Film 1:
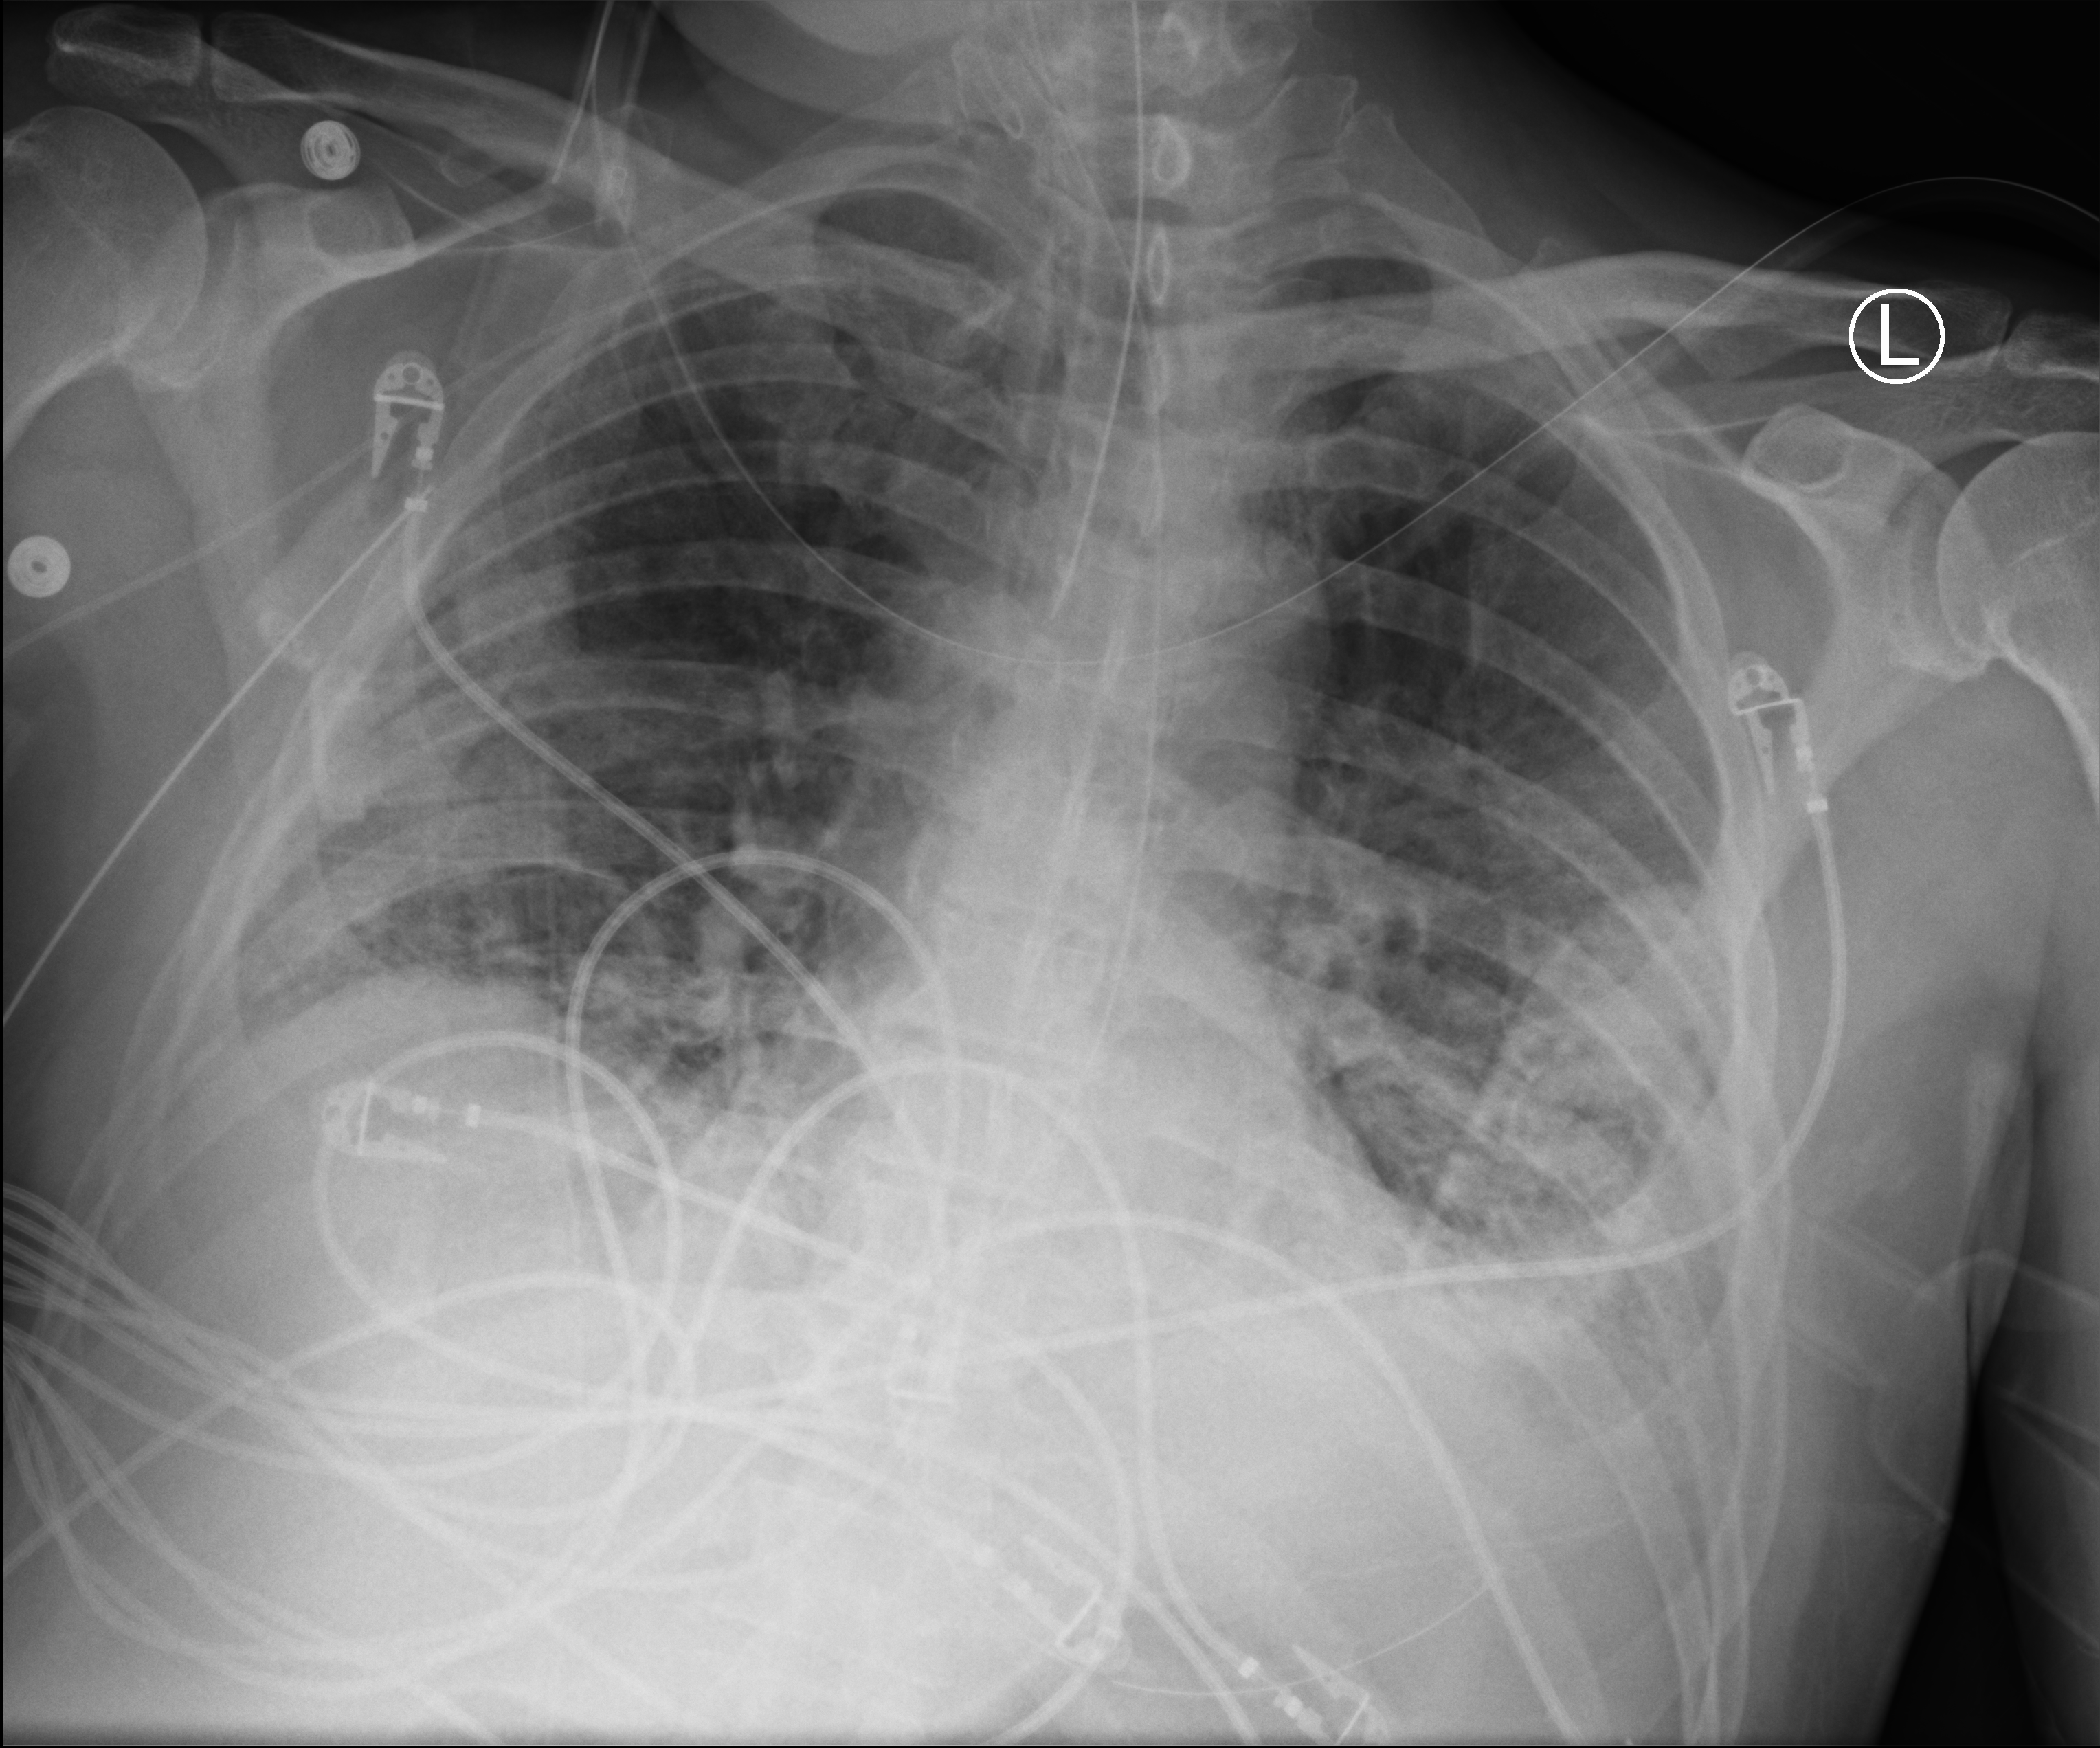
Frontal chest radiograph.
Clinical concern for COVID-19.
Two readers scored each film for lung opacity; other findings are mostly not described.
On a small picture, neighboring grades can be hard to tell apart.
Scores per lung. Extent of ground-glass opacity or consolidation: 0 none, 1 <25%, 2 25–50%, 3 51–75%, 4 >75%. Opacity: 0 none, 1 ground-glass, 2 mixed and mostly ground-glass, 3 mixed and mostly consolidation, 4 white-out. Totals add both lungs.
Reader 1: extent right 2, left 2 (total 4); opacity right 1, left 1 (total 2).
Reader 2: extent right 2, left 3 (total 5); opacity right 1, left 2 (total 3).
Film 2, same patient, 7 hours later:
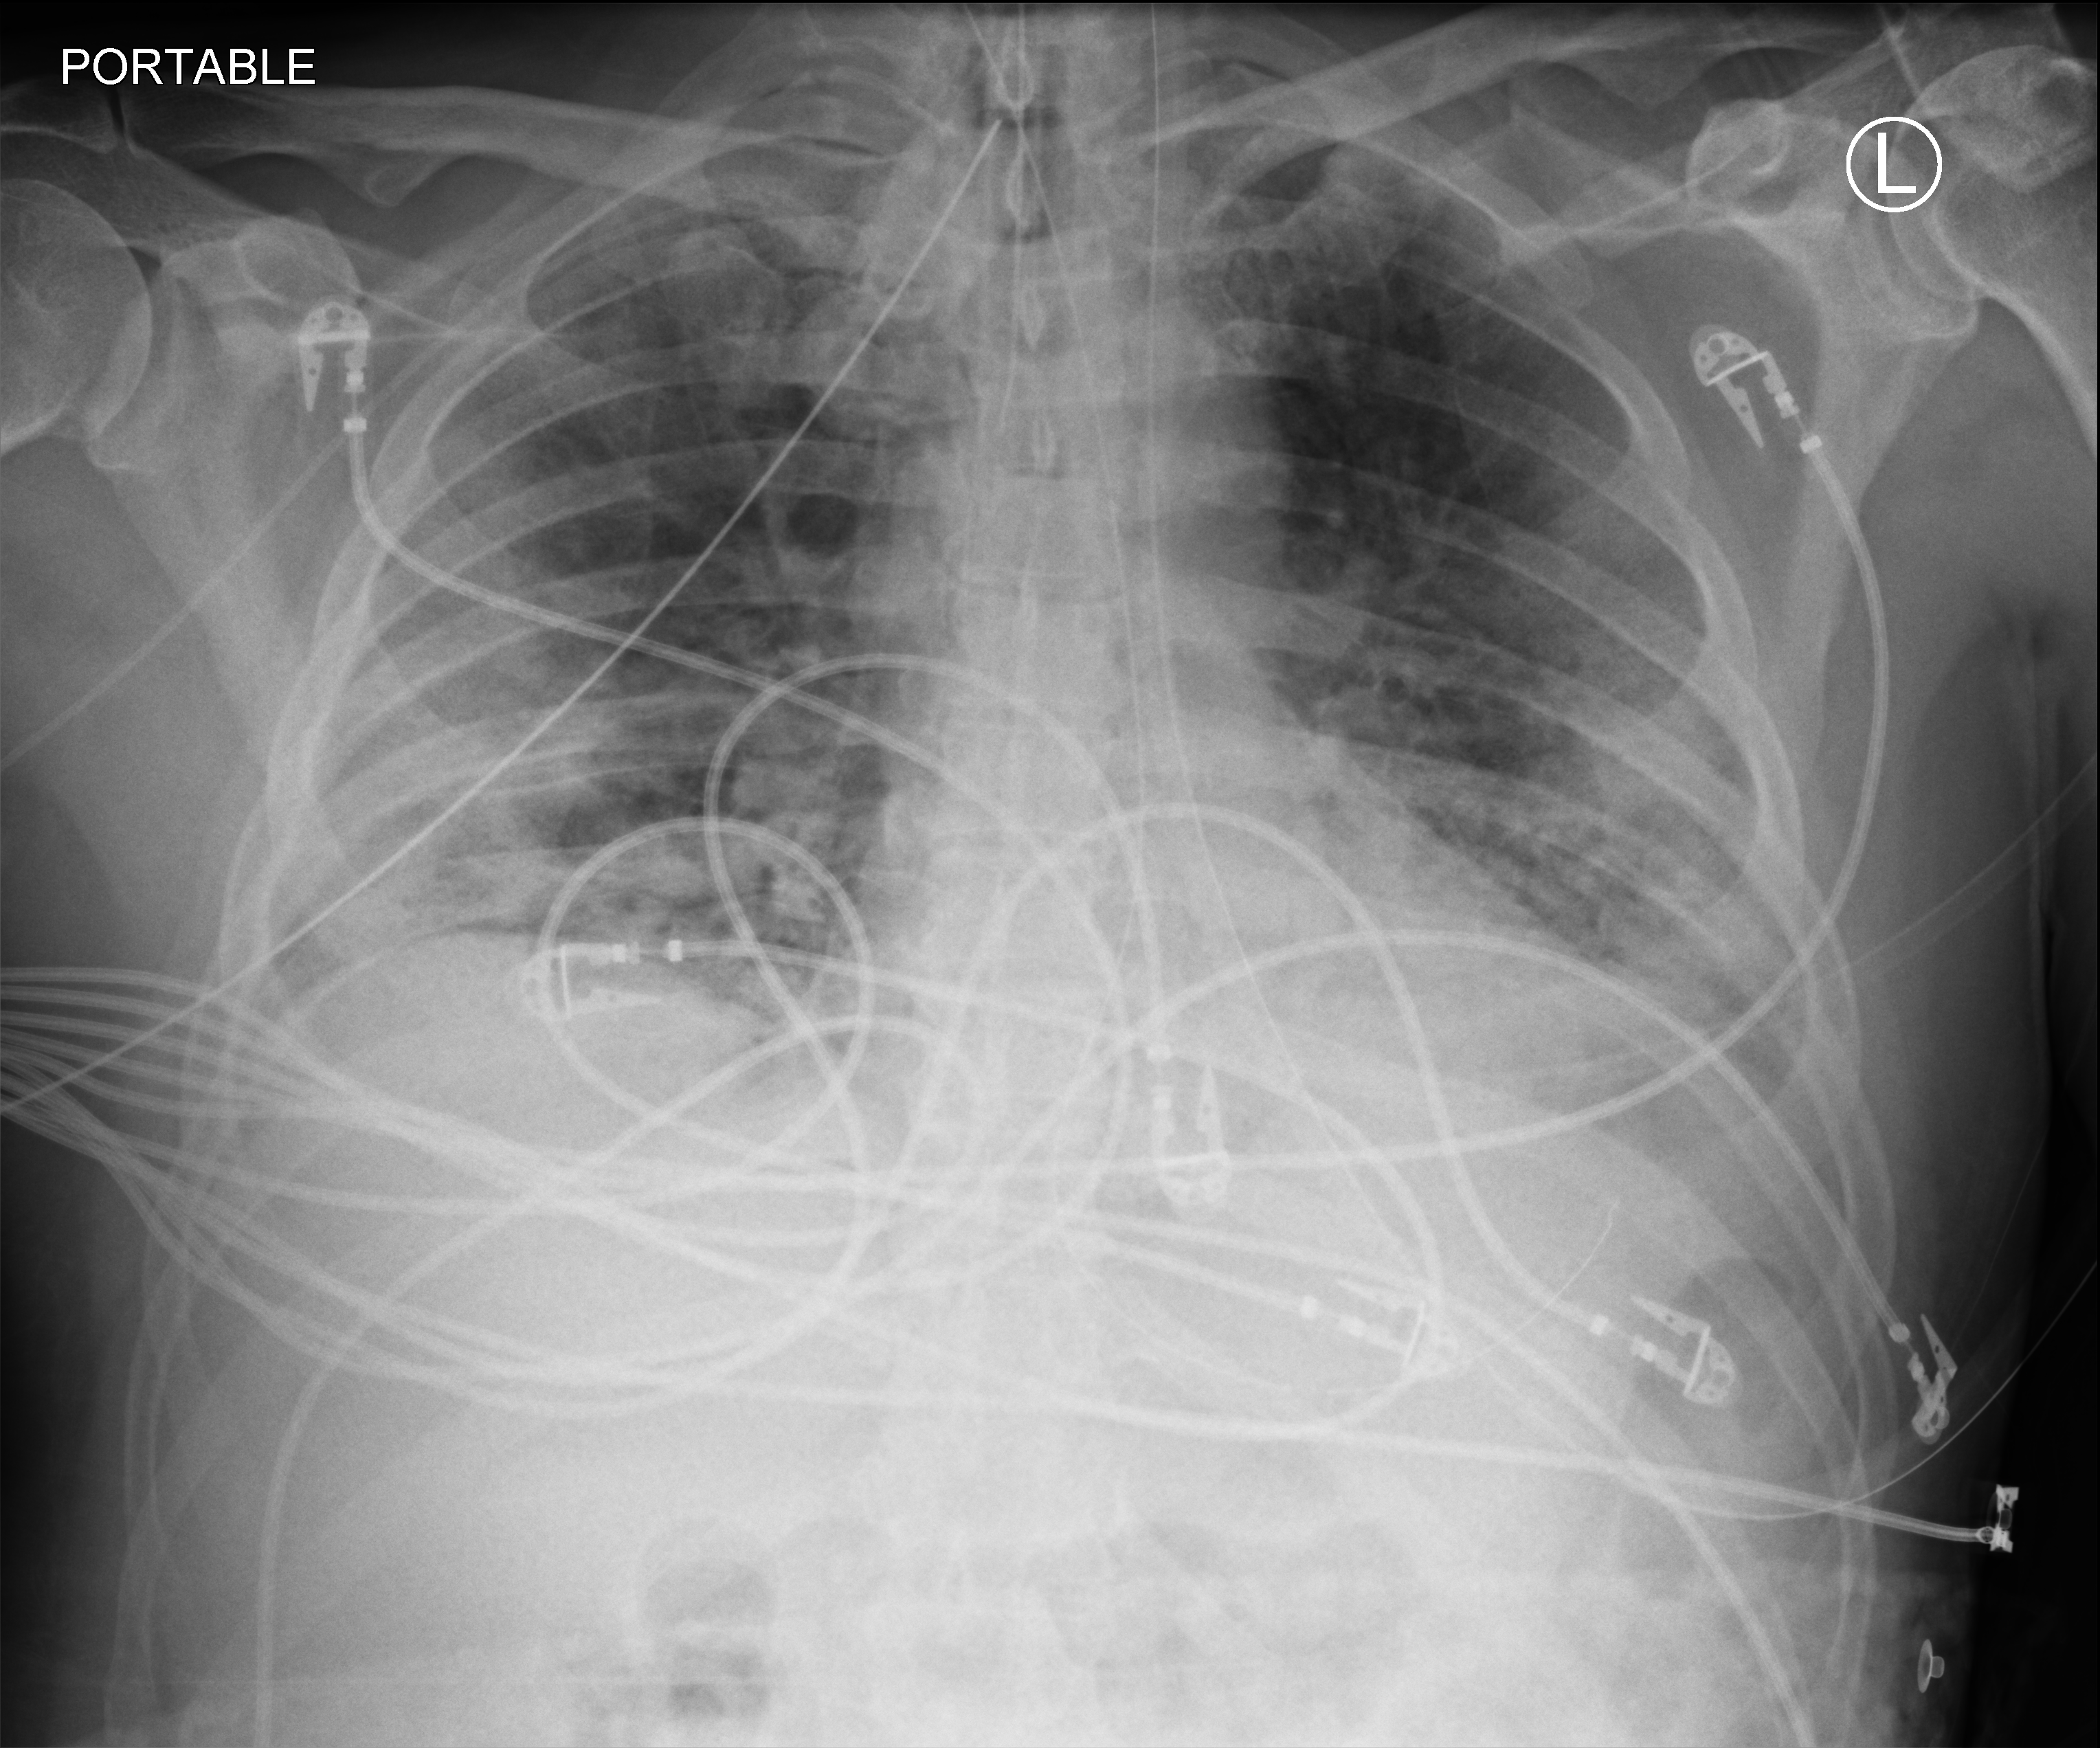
Reader 1: extent right 3, left 3 (total 6); opacity right 1, left 1 (total 2).
Reader 2: extent right 2, left 2 (total 4); opacity right 2, left 2 (total 4).
From the first film to the last, mean total extent rose from 4.5 to 5 of 8.